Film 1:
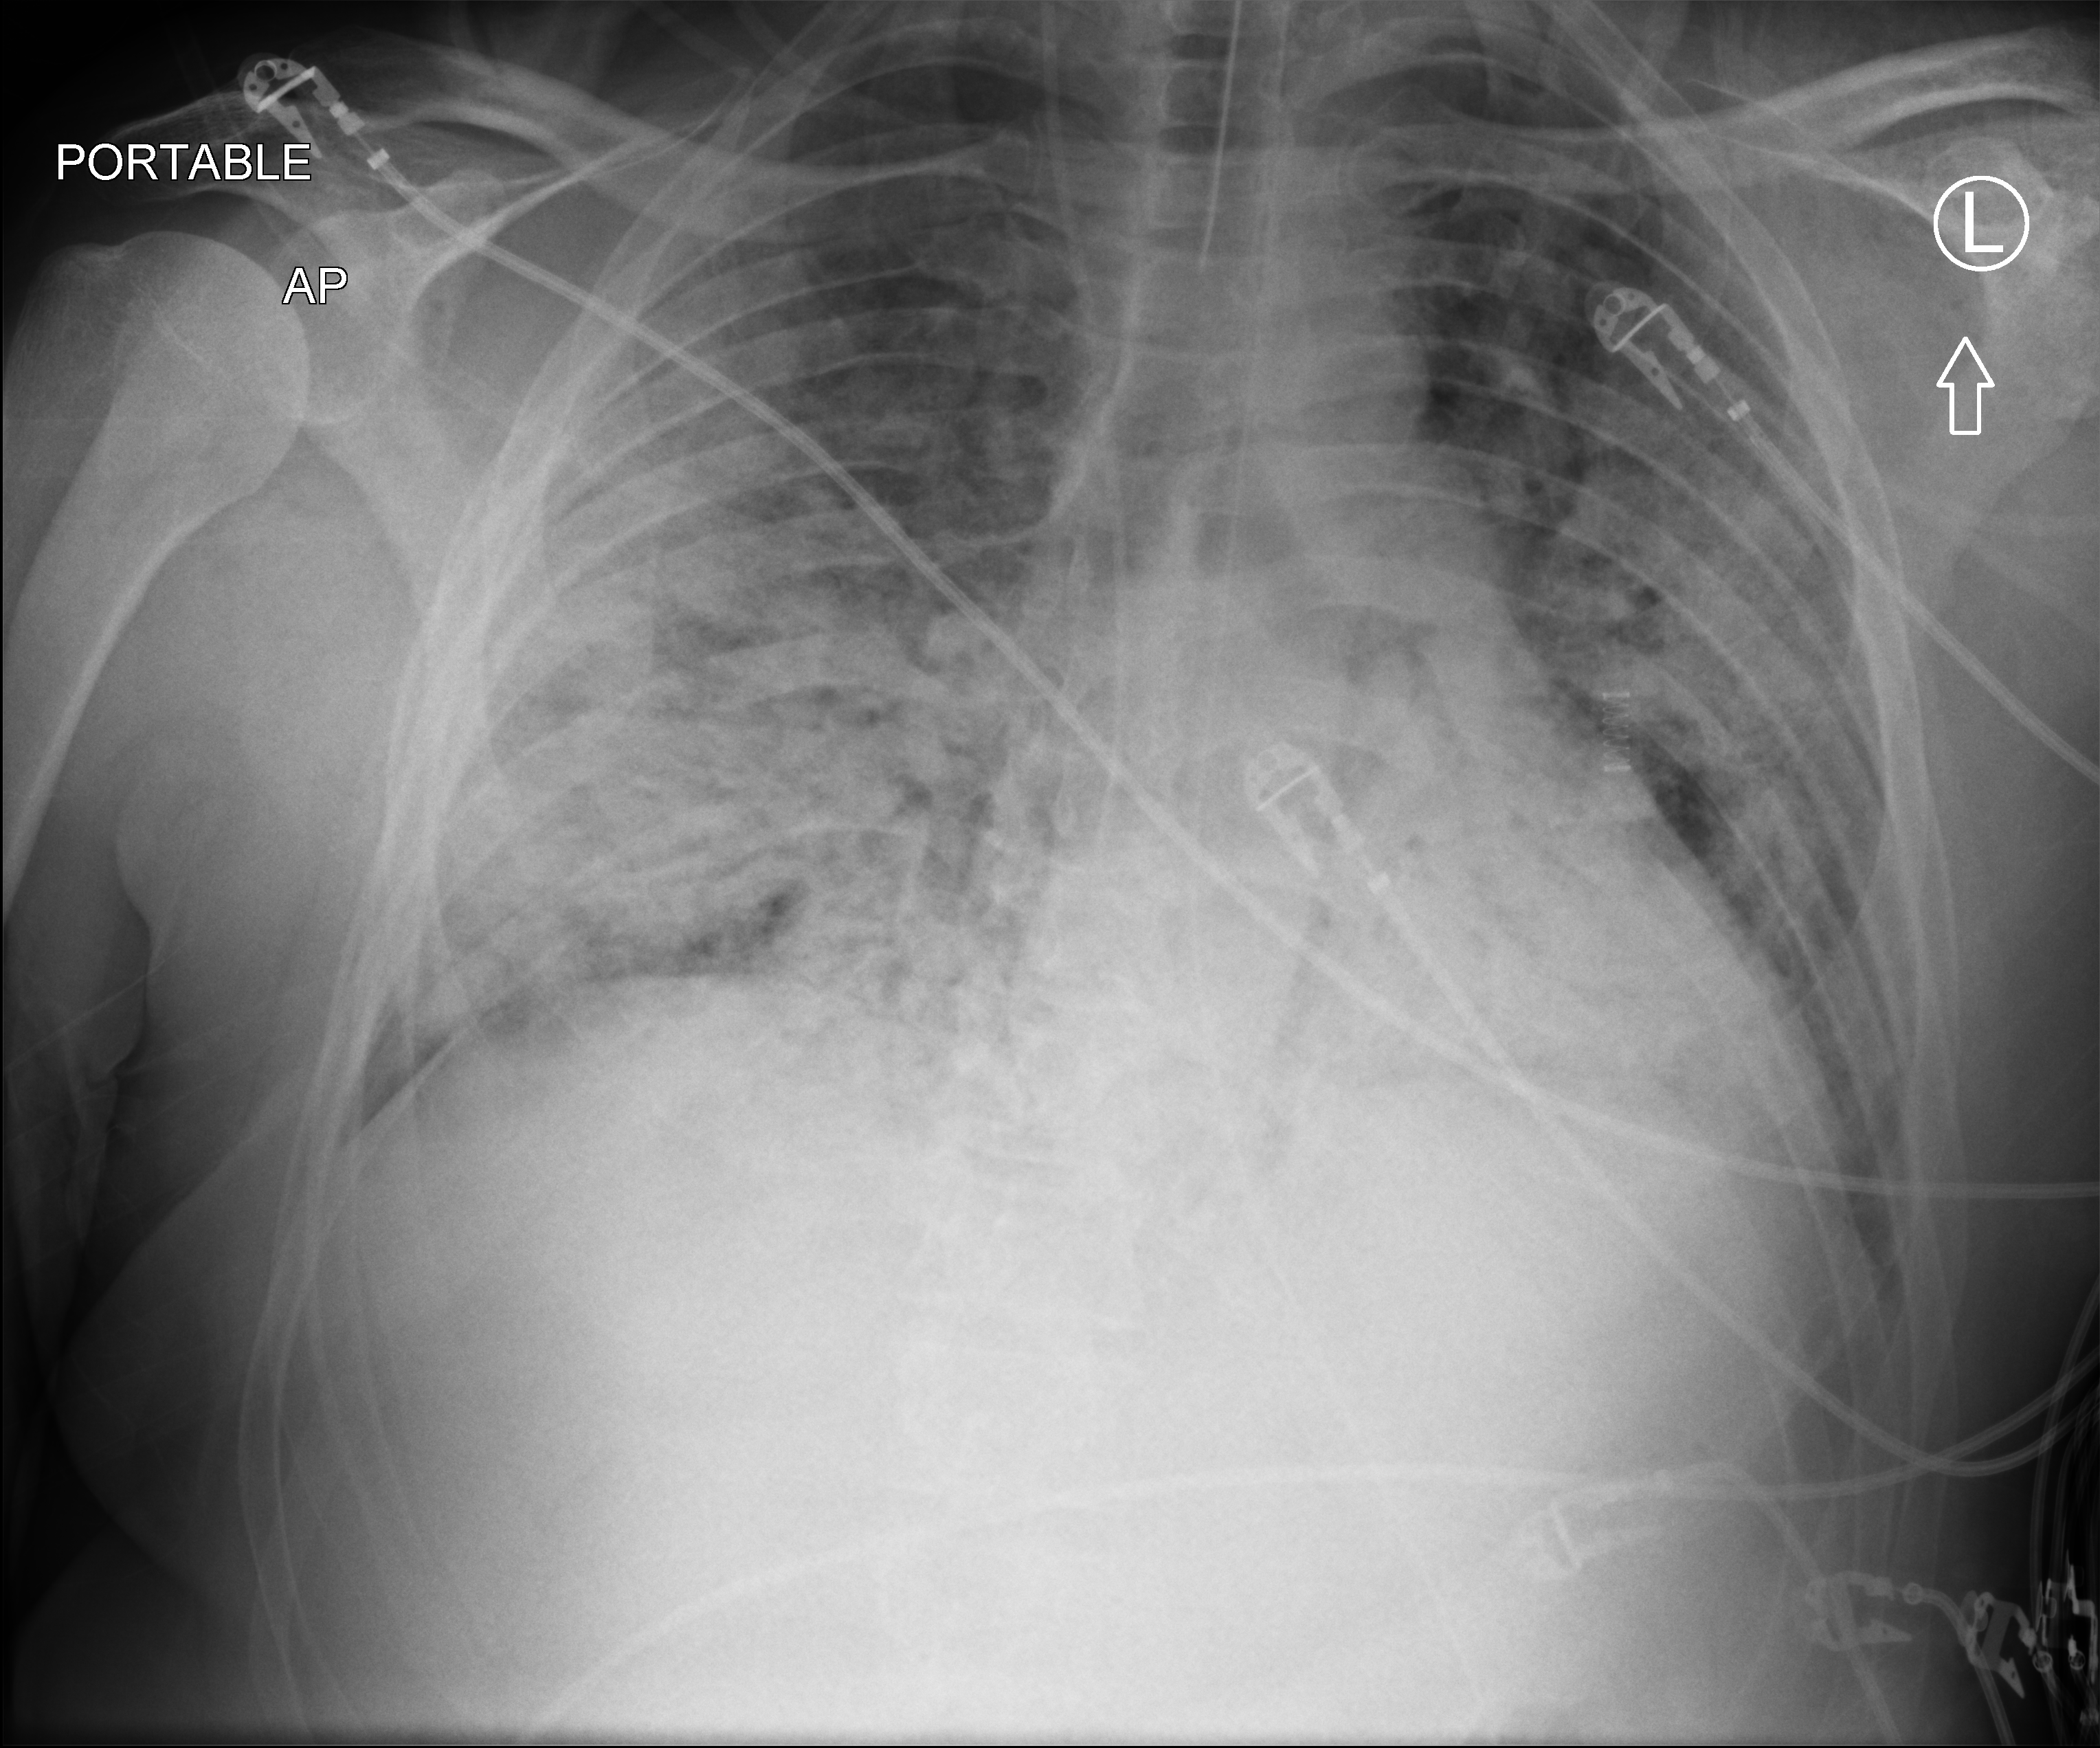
Frontal chest radiograph.
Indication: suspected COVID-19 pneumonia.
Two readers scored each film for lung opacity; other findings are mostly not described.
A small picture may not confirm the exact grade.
Right lung: mixed opacity, mostly consolidation, involving 51–100% (readers differ). Left lung: mixed opacity, mostly consolidation, involving 51–100% (readers differ).
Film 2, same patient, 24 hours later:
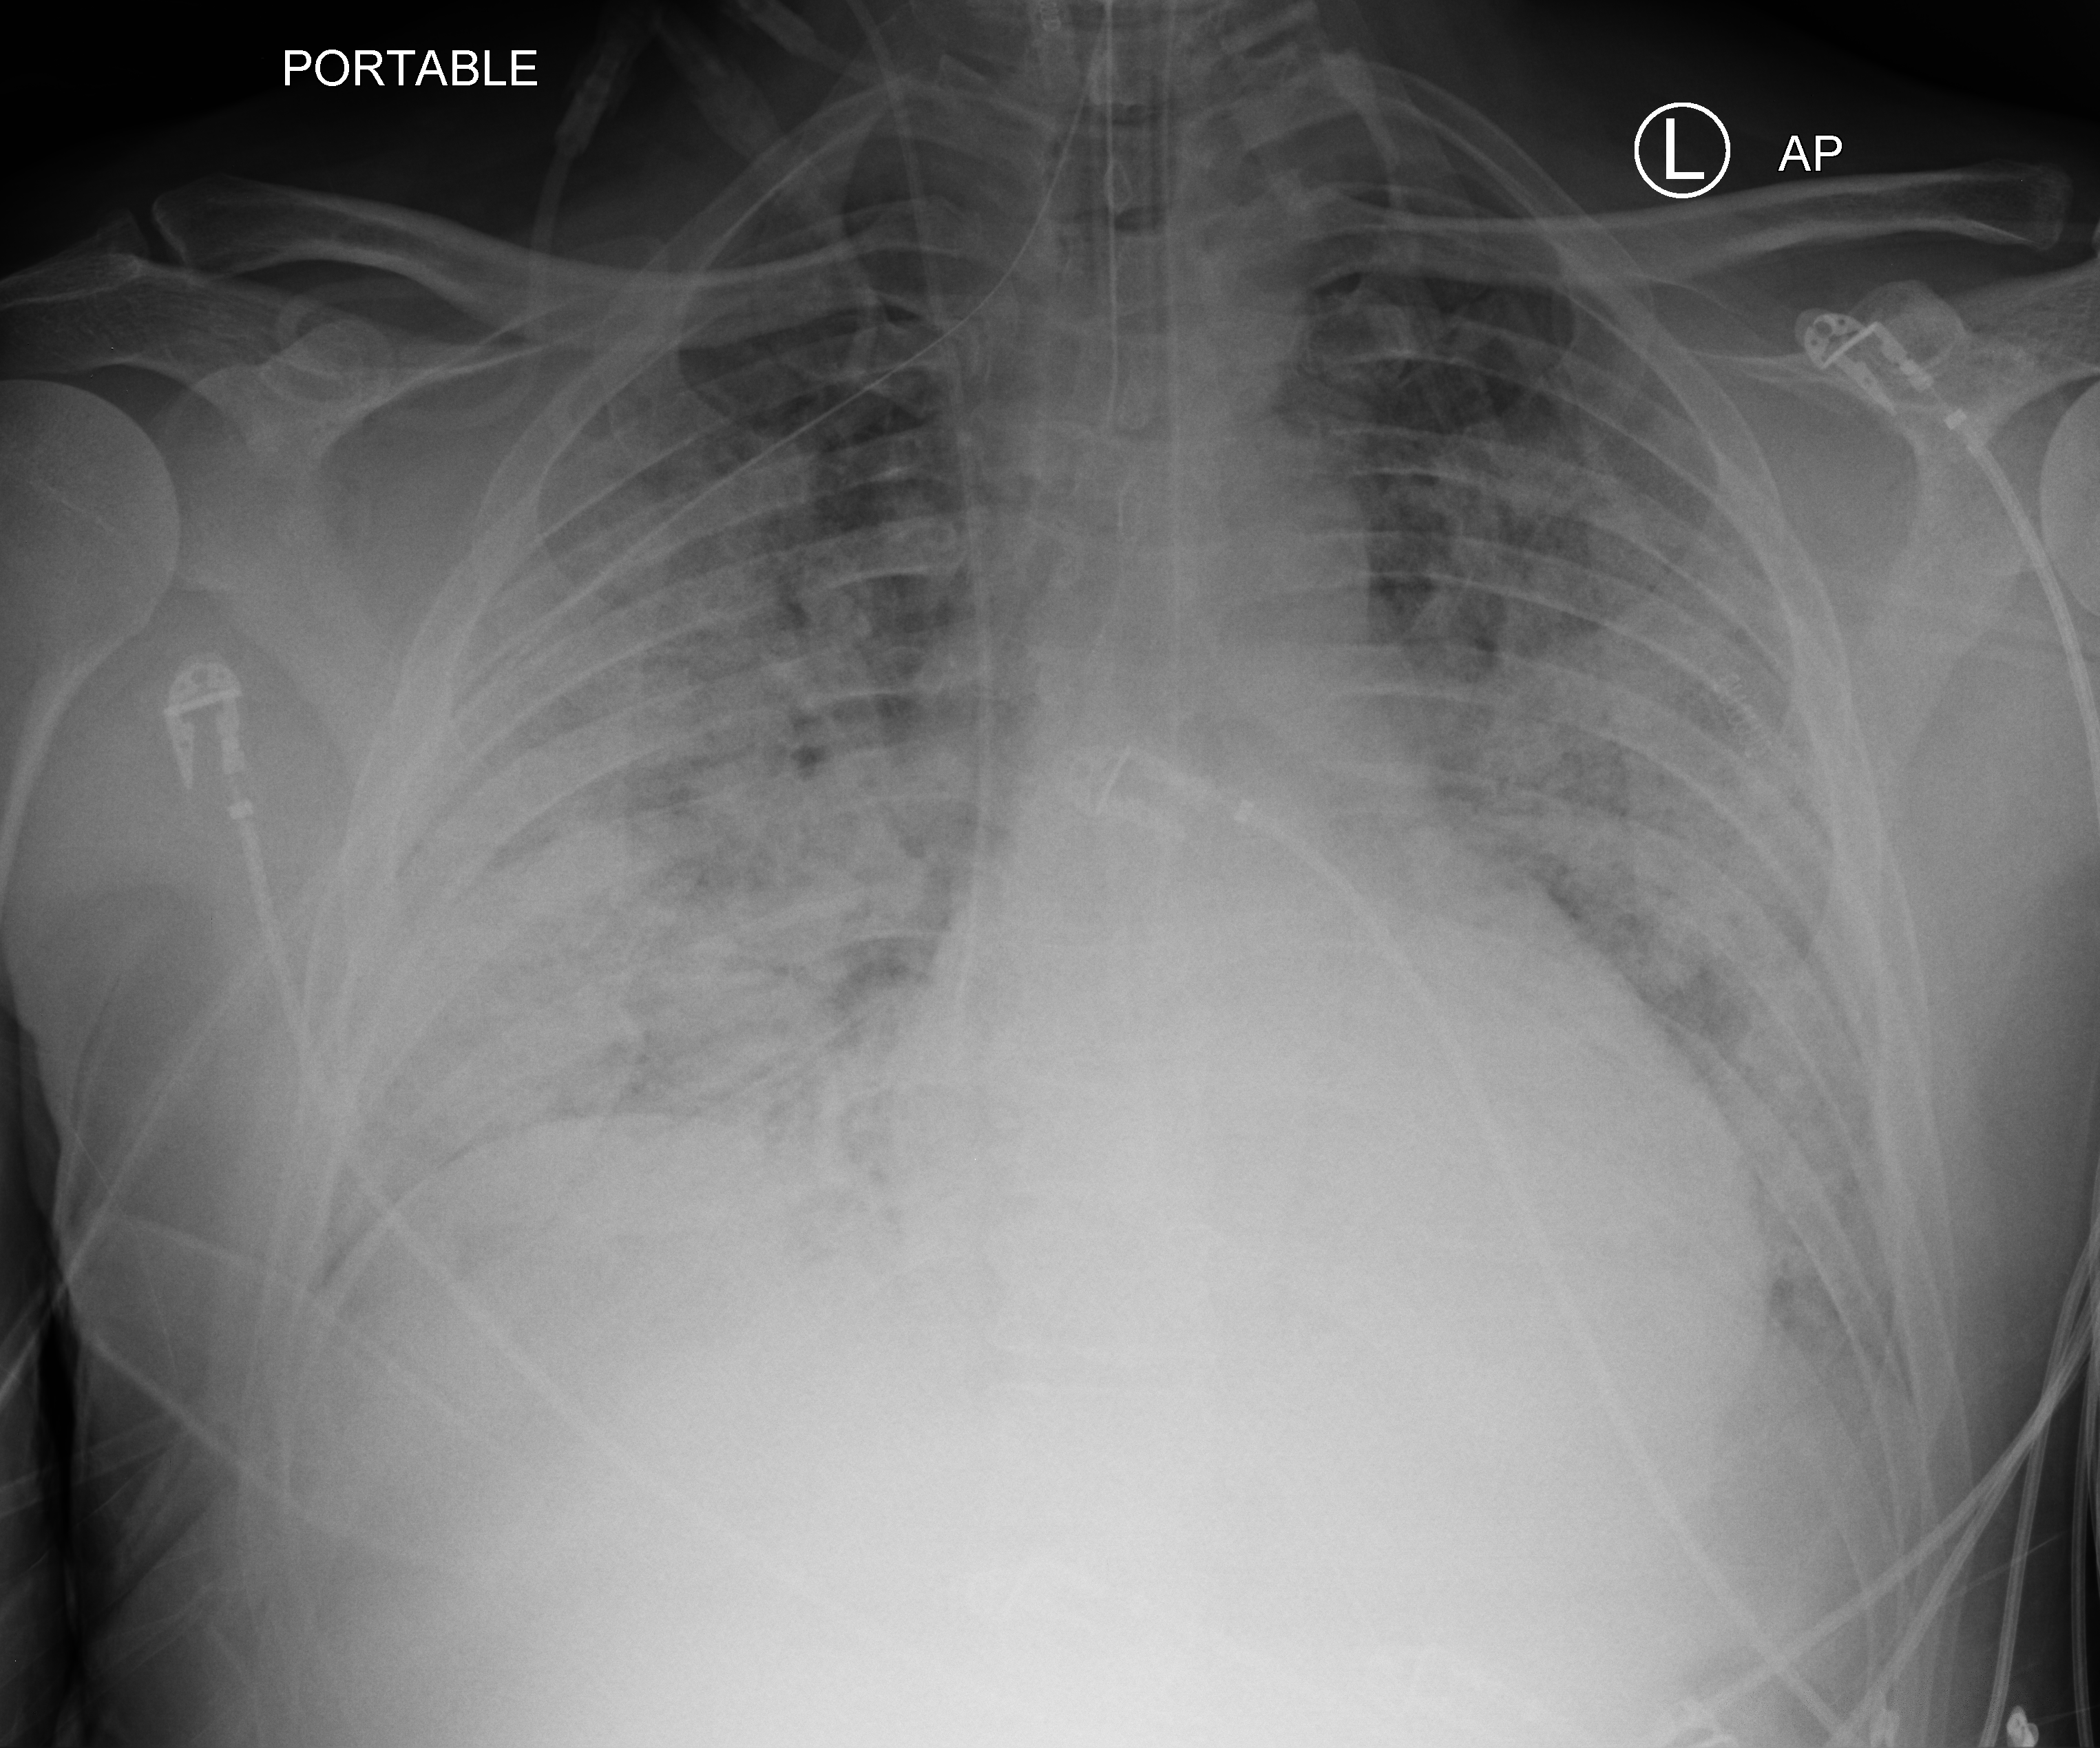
Right lung: mixed opacity, mostly consolidation, involving 51–100% (readers differ). Left lung: mixed opacity, mostly consolidation, involving 51–100% (readers differ).
Mean total extent is 7 of 8 on both the first and the last film.